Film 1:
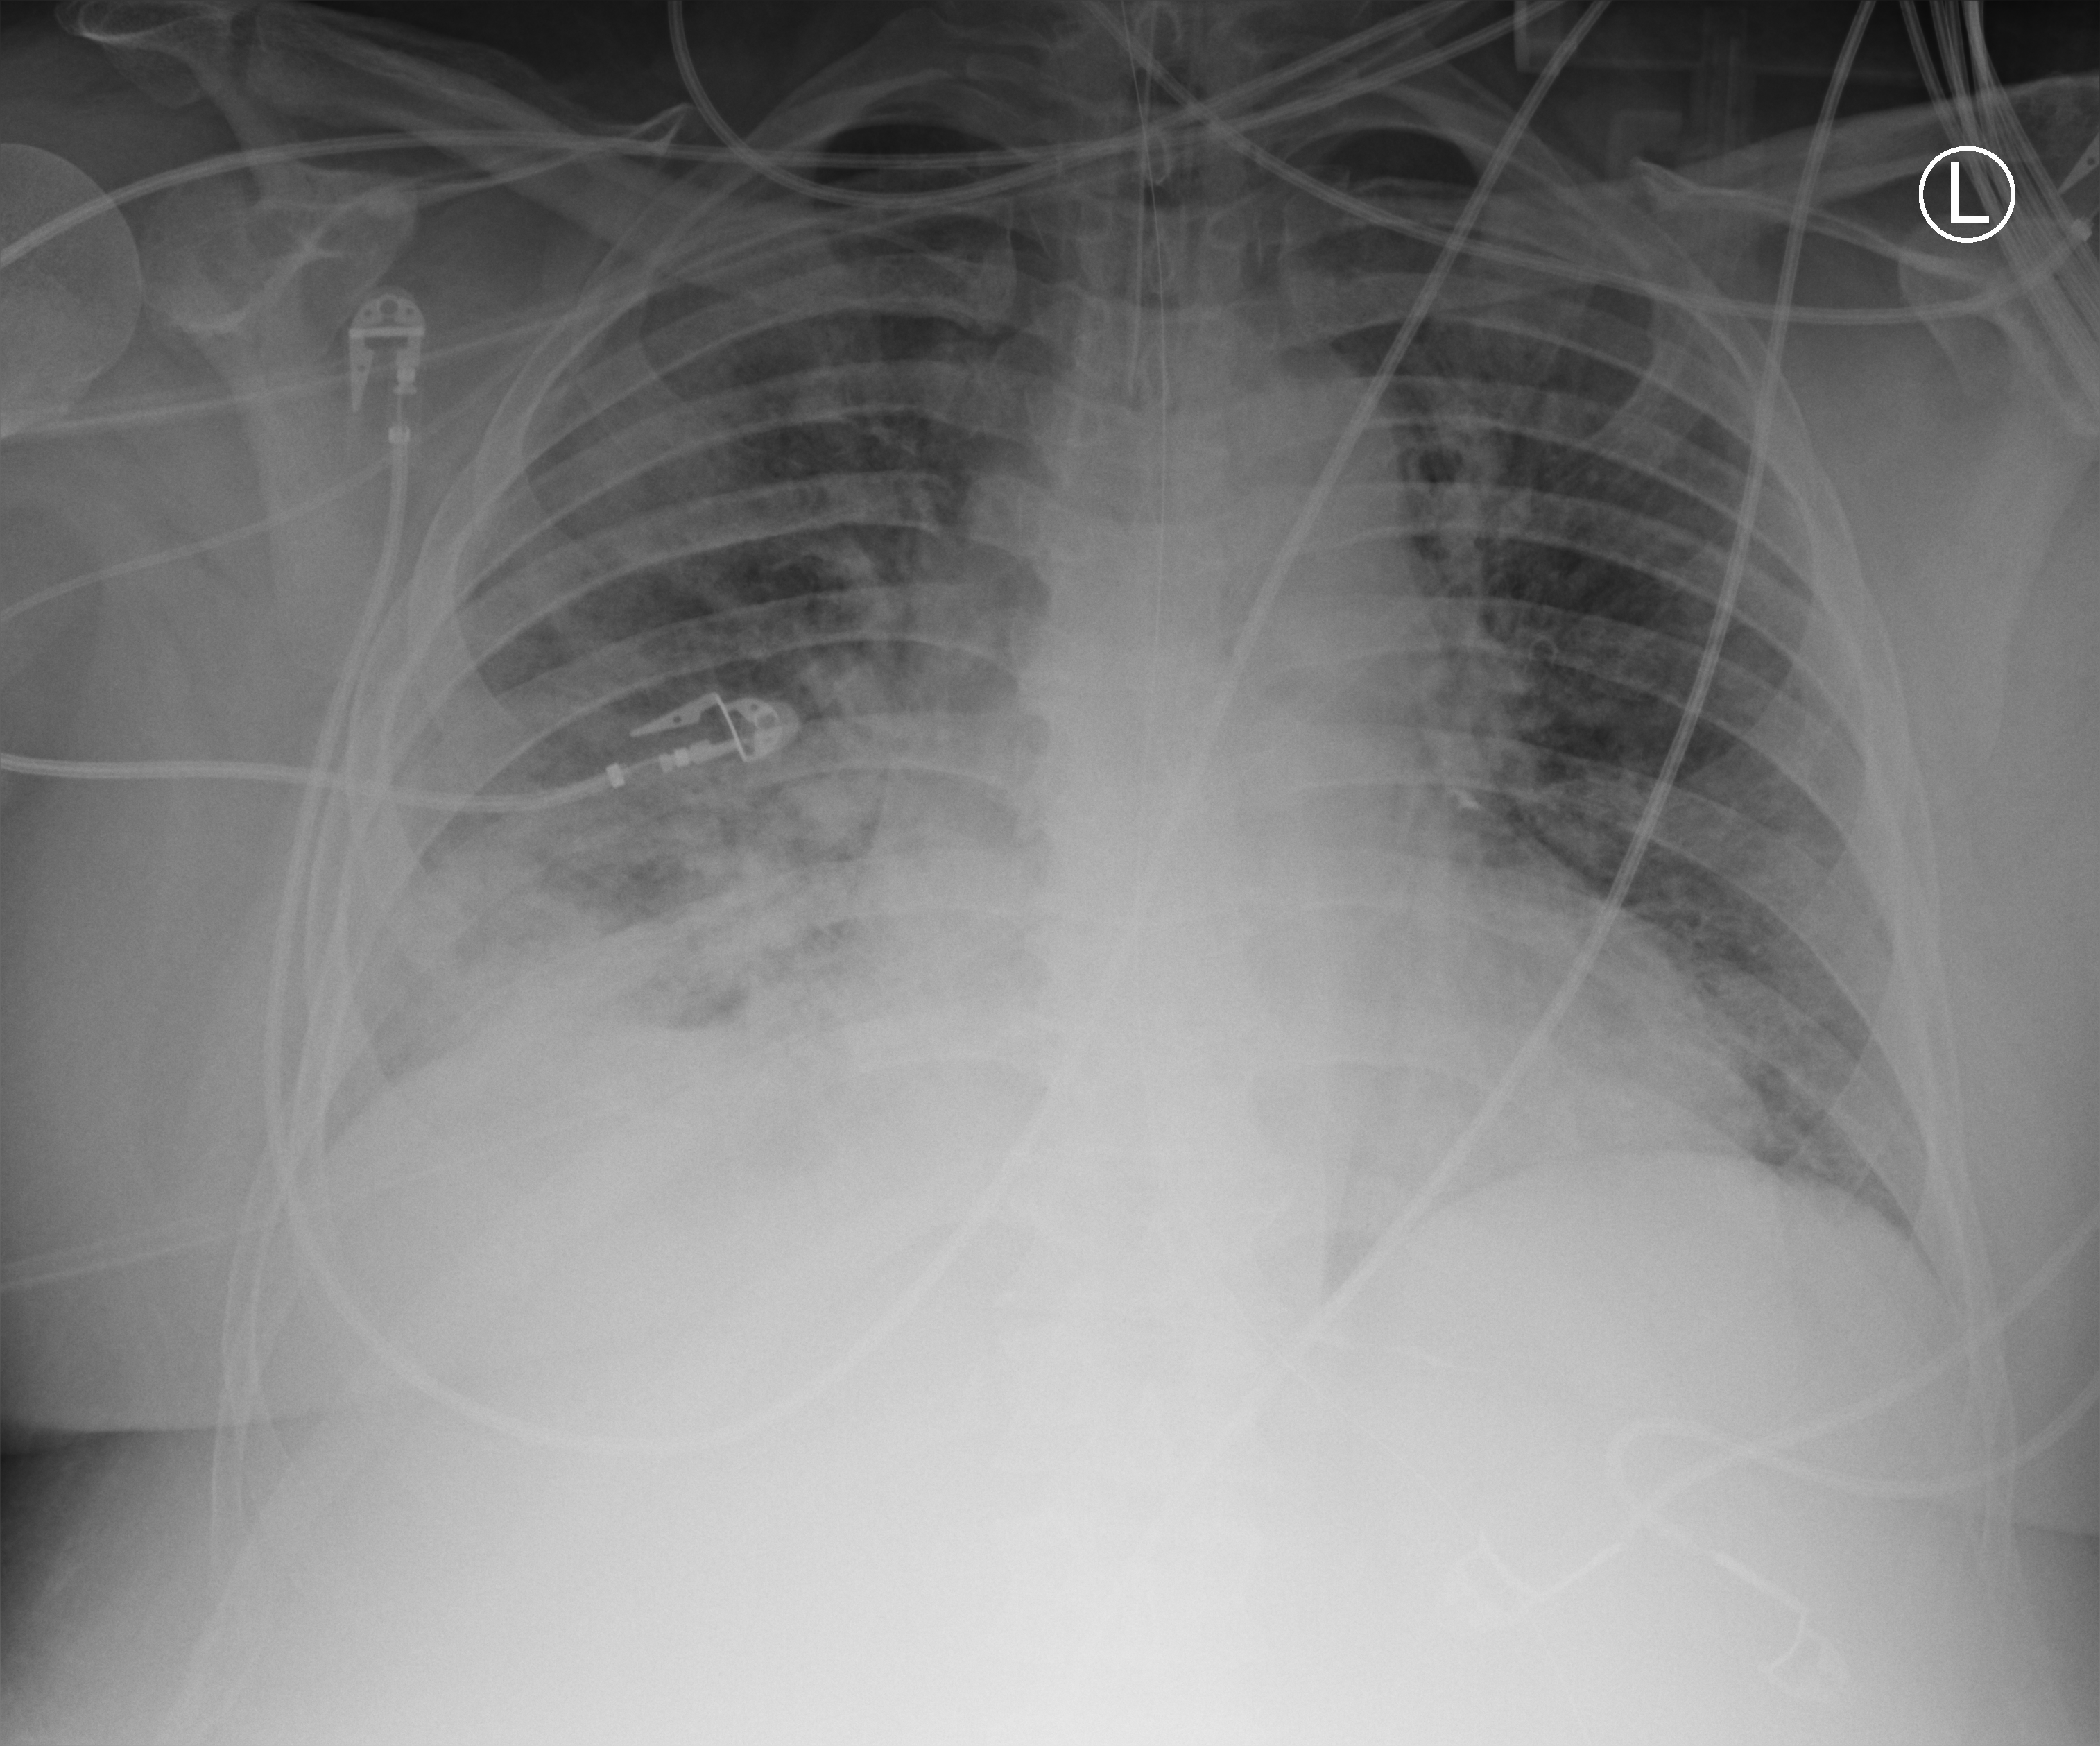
Frontal chest film.
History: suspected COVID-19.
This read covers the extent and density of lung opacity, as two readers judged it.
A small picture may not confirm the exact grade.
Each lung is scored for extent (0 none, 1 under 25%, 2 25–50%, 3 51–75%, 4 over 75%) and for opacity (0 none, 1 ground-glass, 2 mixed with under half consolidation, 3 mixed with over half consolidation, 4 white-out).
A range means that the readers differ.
Right lung extent 4, opacity 3; left lung extent 2–3, opacity 1–2. Mean totals: extent 6.5 of 8, opacity 4.5 of 8.
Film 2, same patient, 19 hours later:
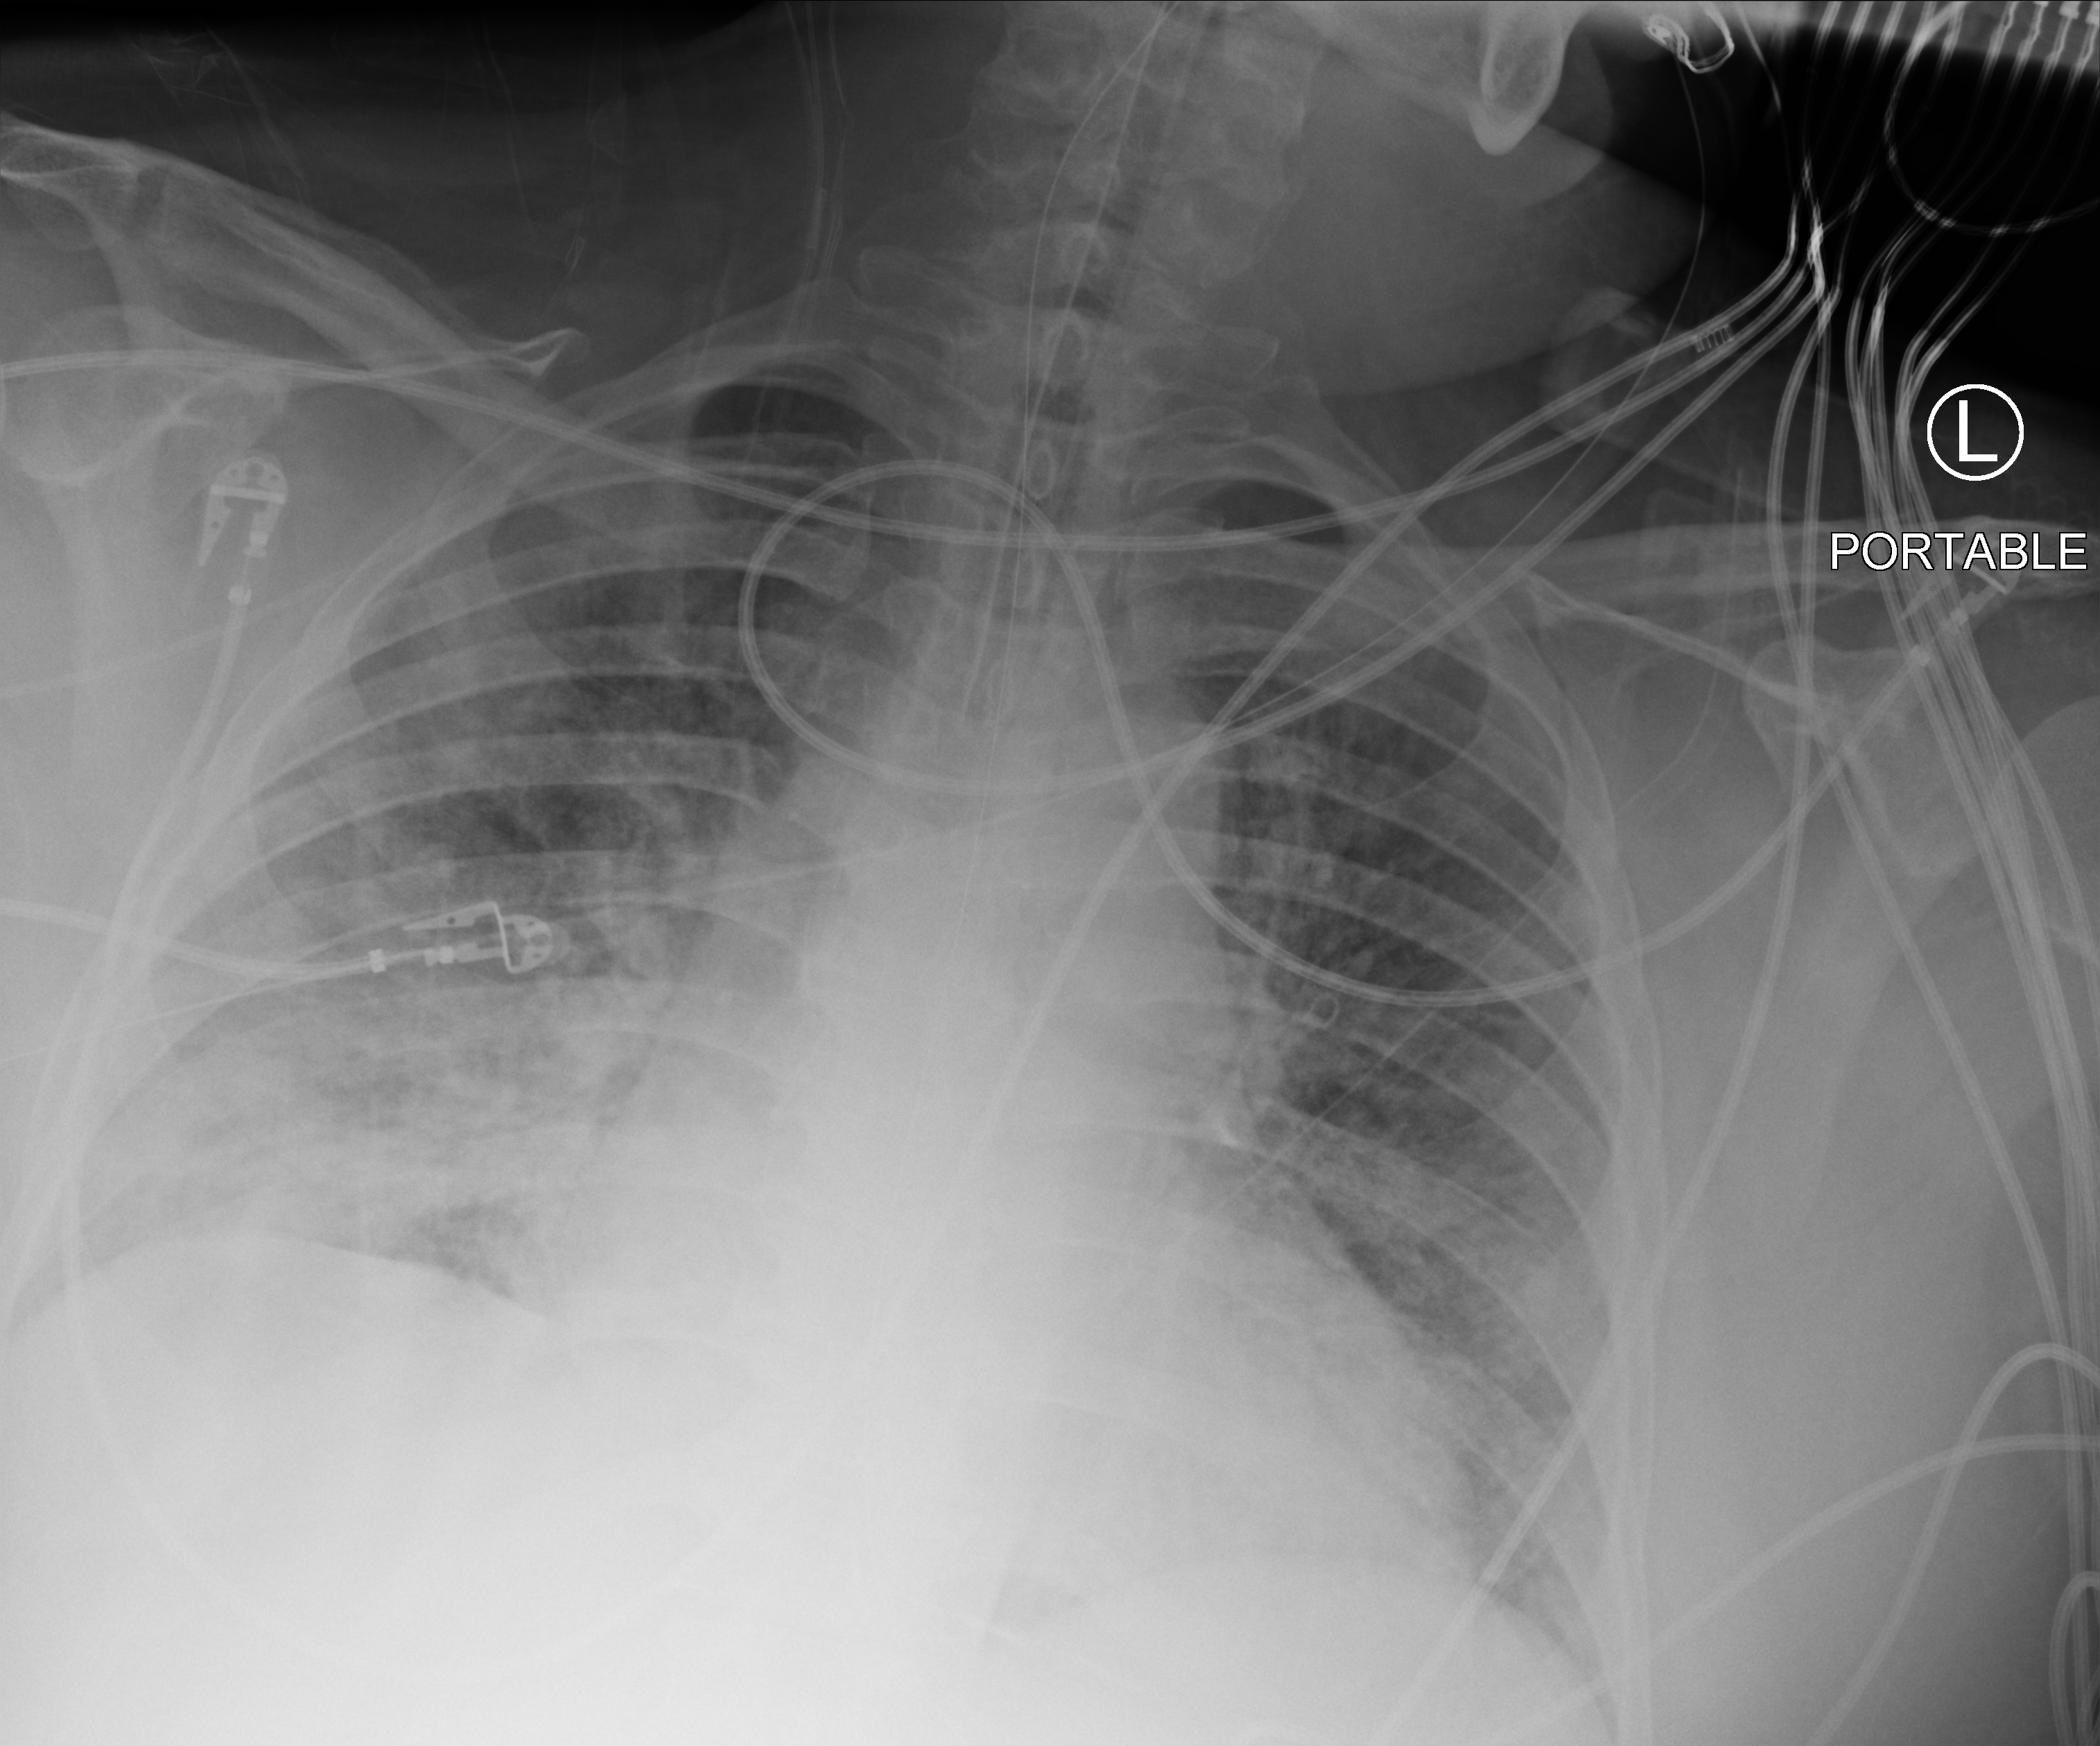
Right lung extent 3–4, opacity 2–3; left lung extent 2, opacity 1–2. Mean totals: extent 5.5 of 8, opacity 4 of 8.
From the first film to the last, mean total extent fell from 6.5 to 5.5 of 8.